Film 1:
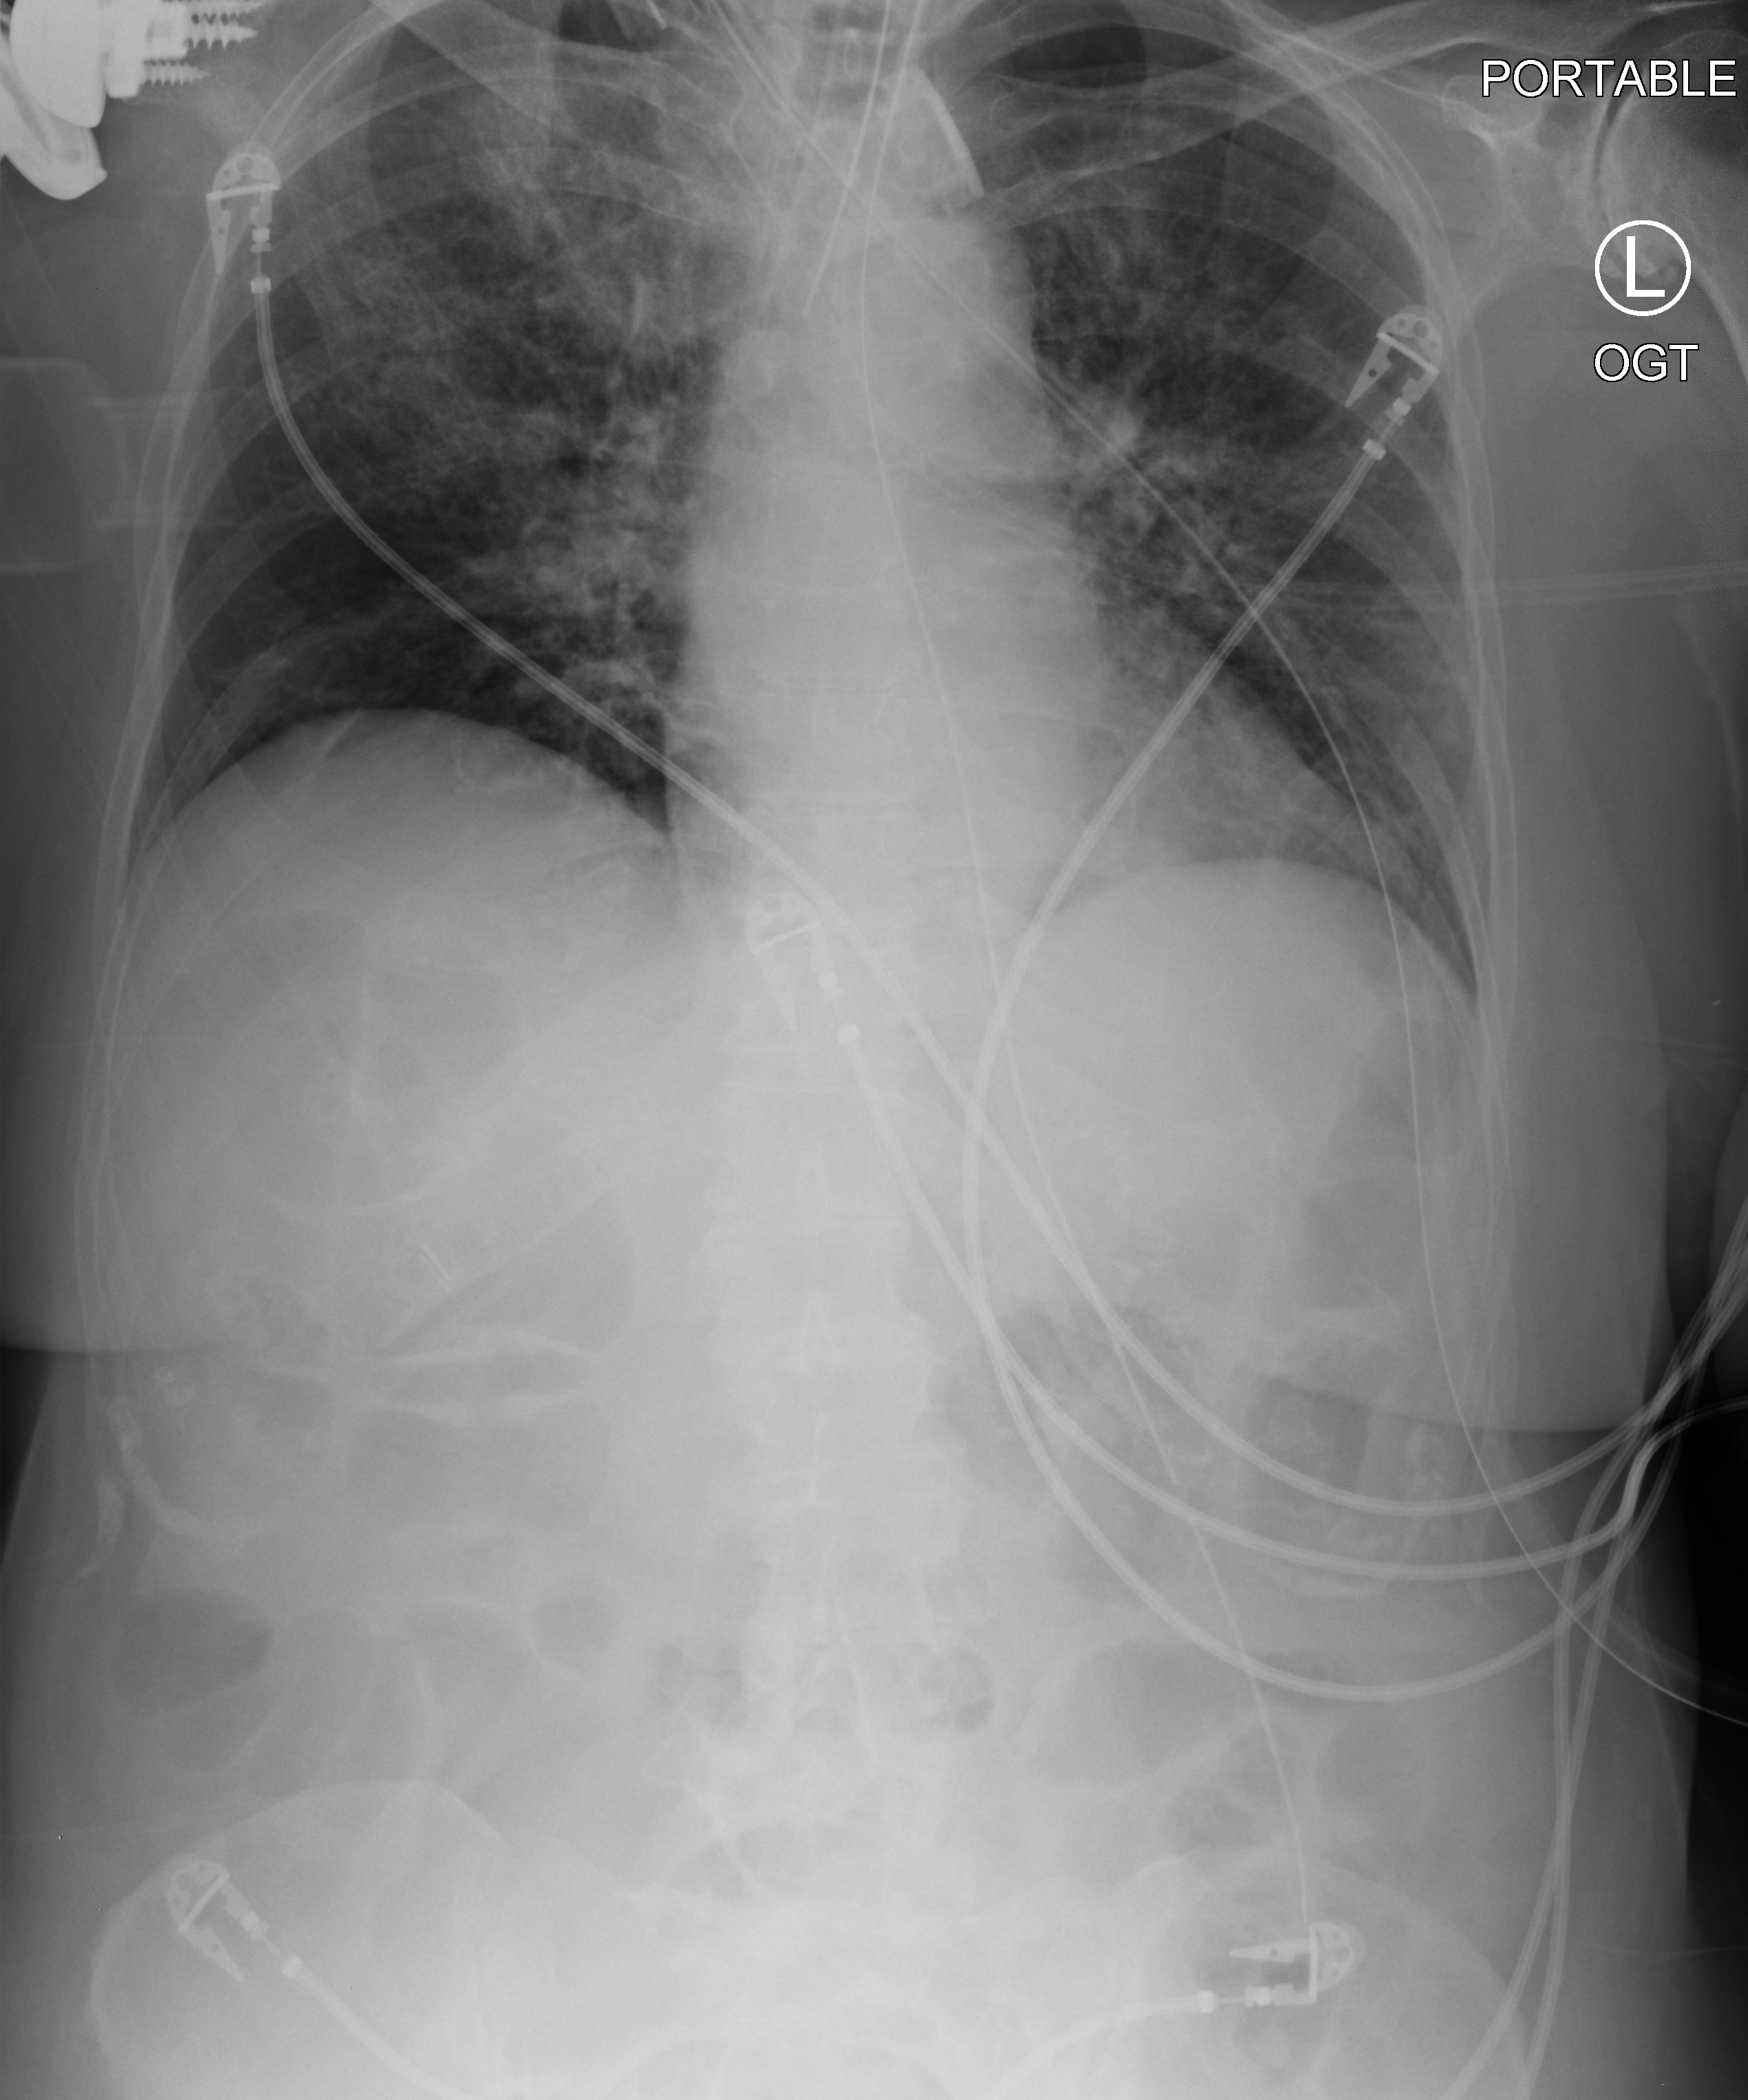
Frontal chest film.
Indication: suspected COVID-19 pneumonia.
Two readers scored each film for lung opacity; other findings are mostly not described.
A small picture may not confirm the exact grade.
Right lung: mixed opacity, mostly ground-glass, involving 51–75%. Left lung: ground-glass opacity, involving 25–75% (readers differ).
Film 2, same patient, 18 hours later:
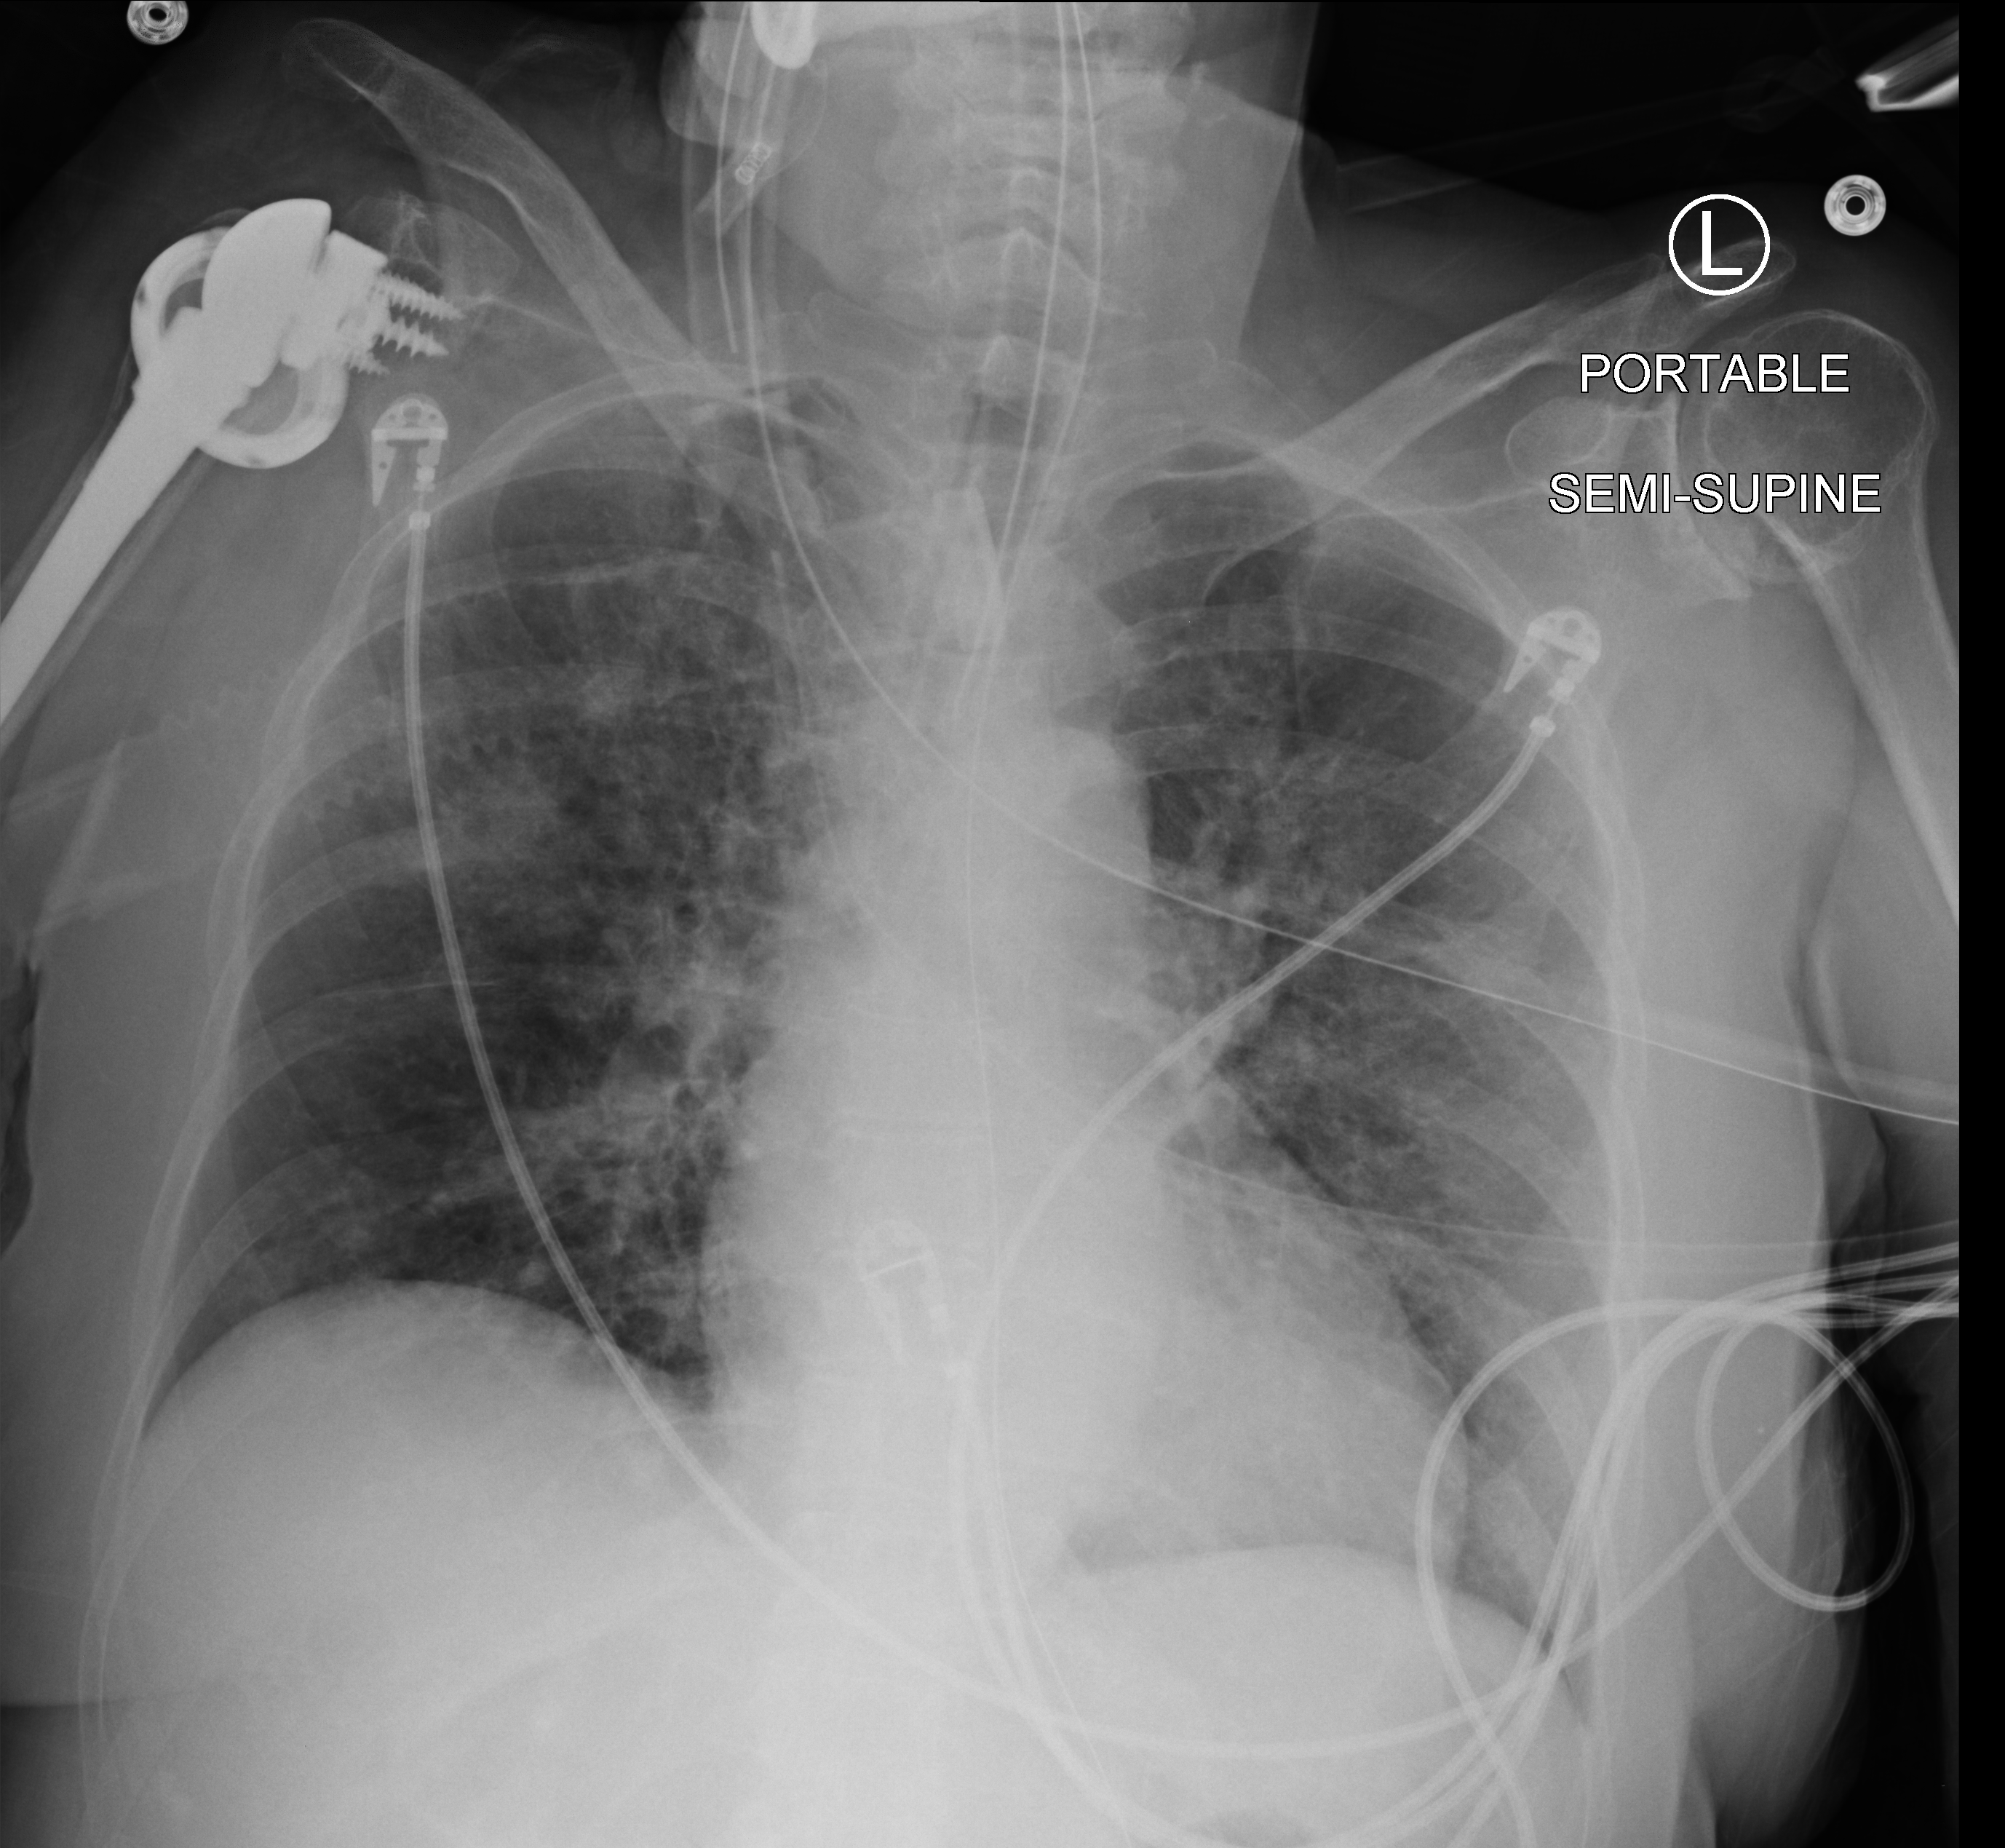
Right lung: ground-glass opacity, involving 25–50%. Left lung: ground-glass opacity, involving 25–75% (readers differ).
From the first film to the last, mean total extent fell from 5.5 to 4.5 of 8.